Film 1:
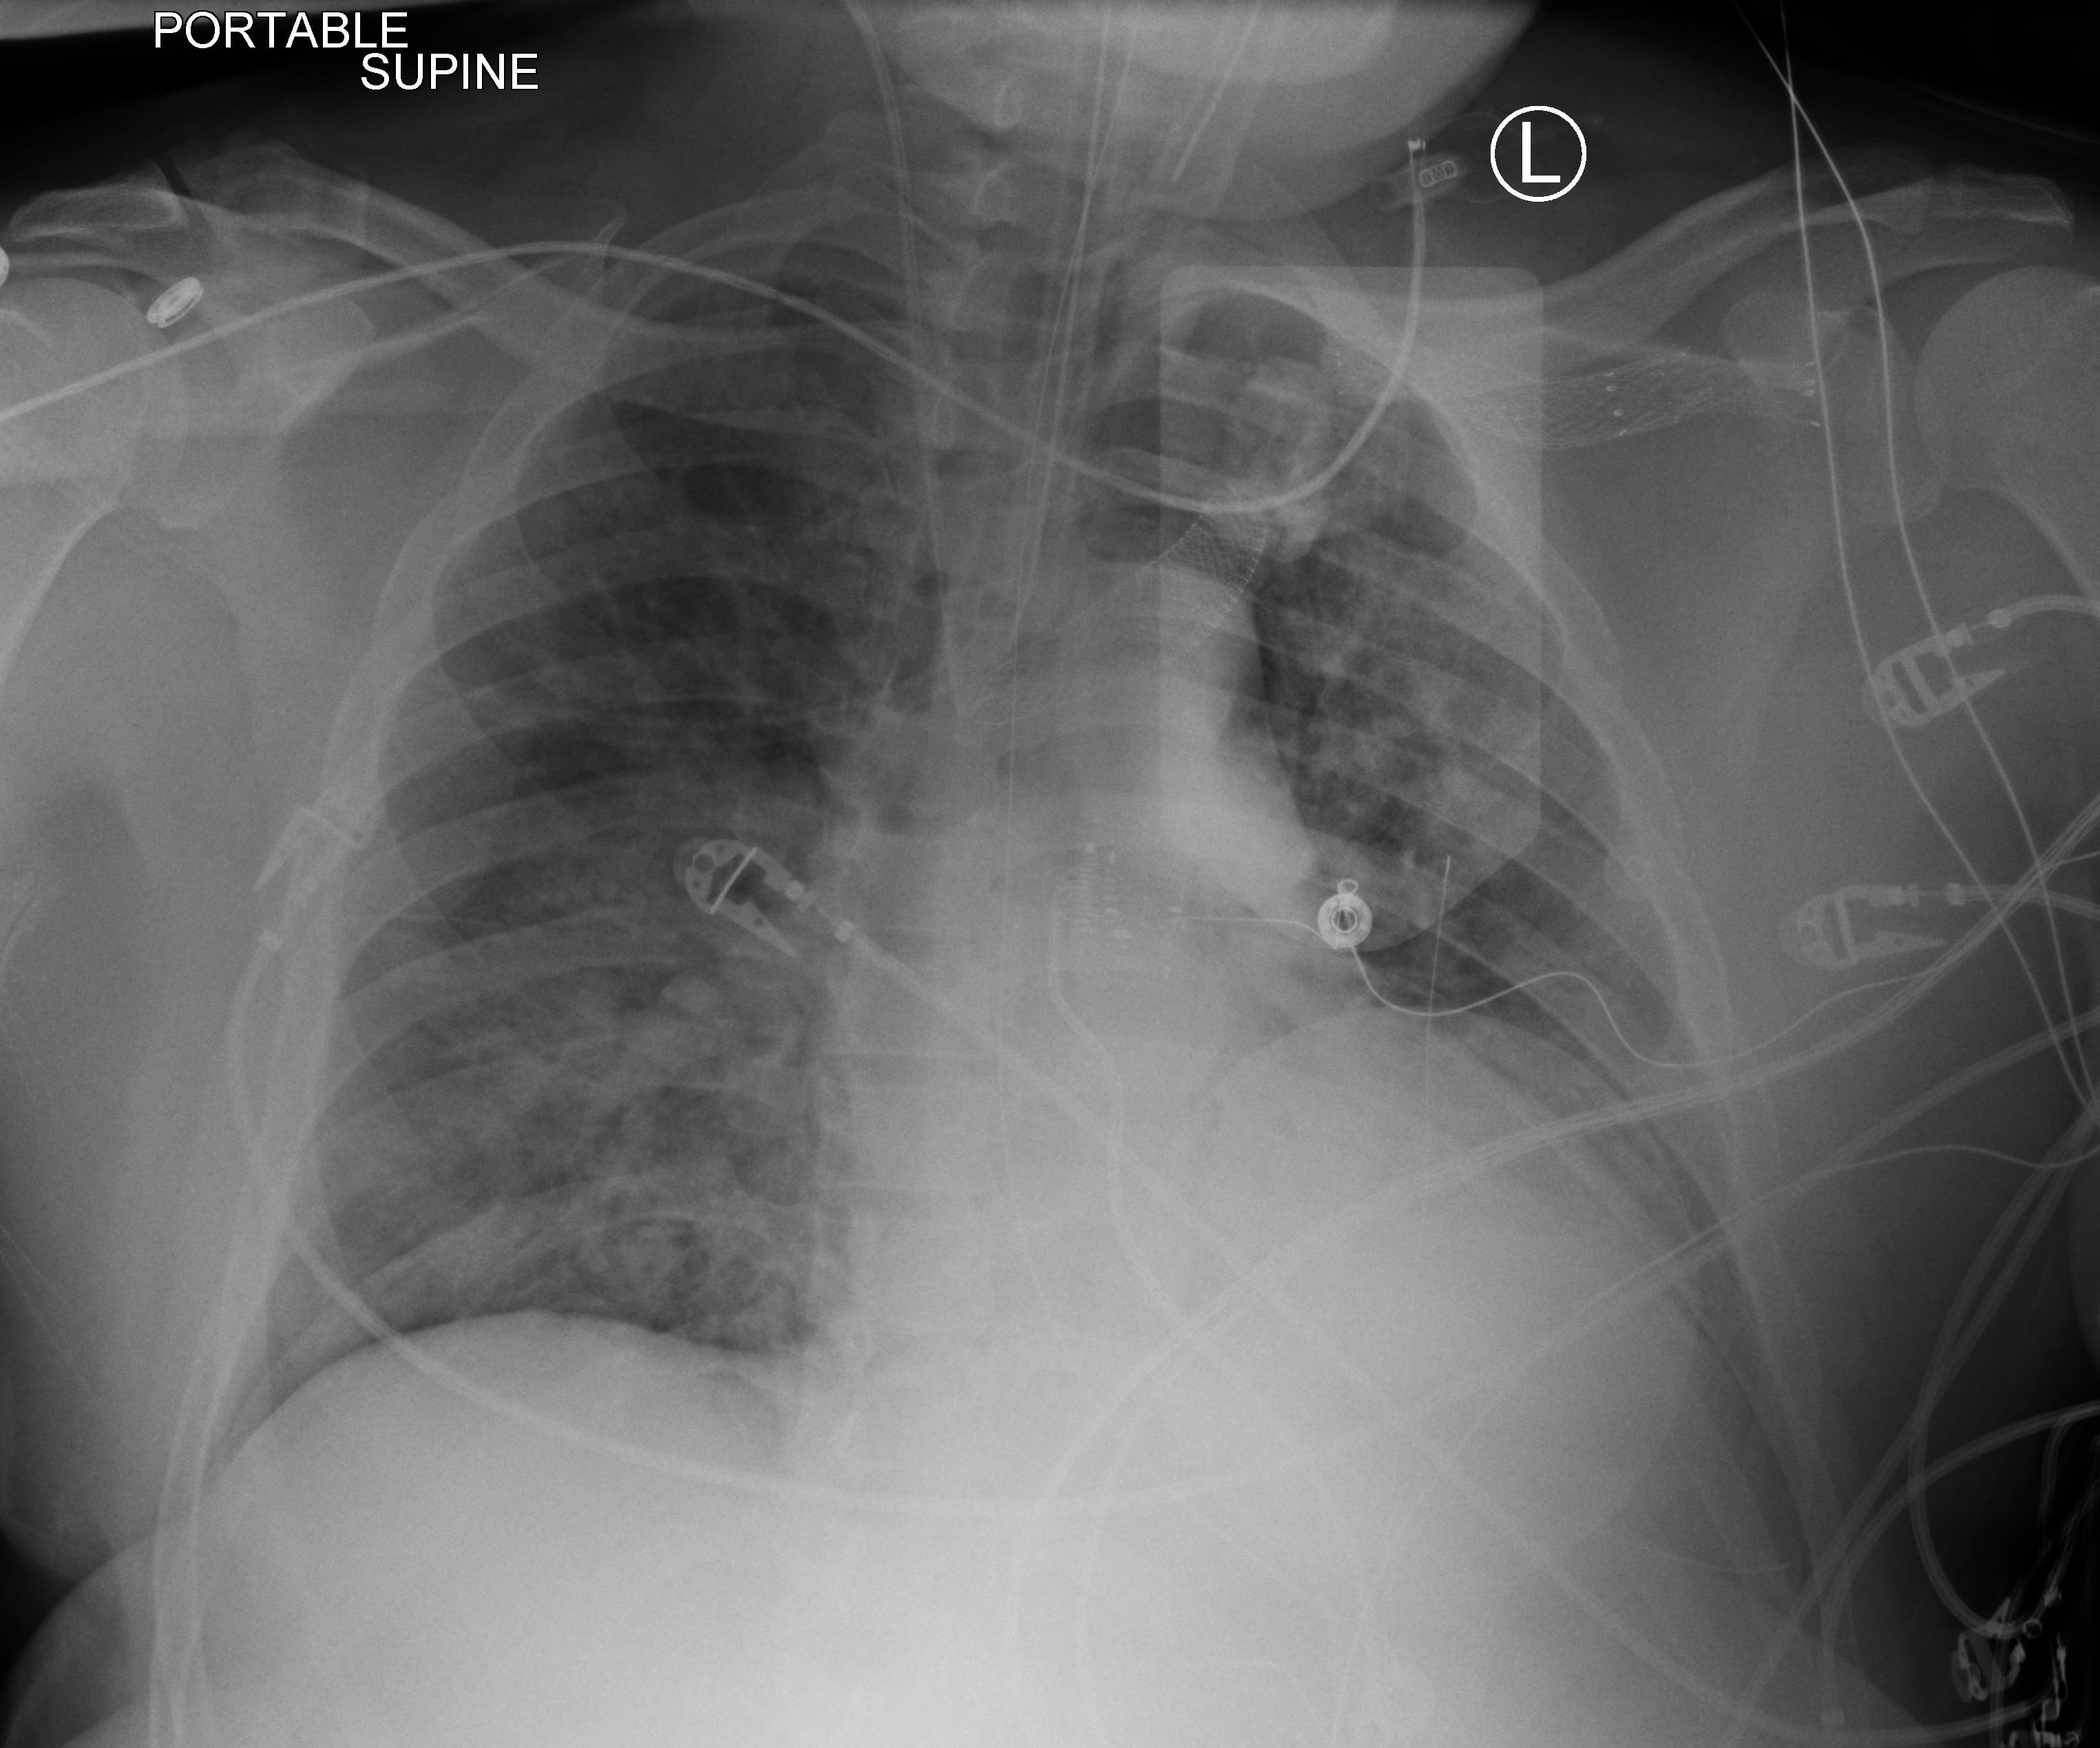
Frontal chest radiograph.
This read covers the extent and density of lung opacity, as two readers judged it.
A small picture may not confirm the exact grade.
Right lung: mixed opacity, mostly ground-glass, involving 51–100% (readers differ). Left lung: mixed opacity, mostly ground-glass, involving over 75%.
Note: pacer pads over the left lung.
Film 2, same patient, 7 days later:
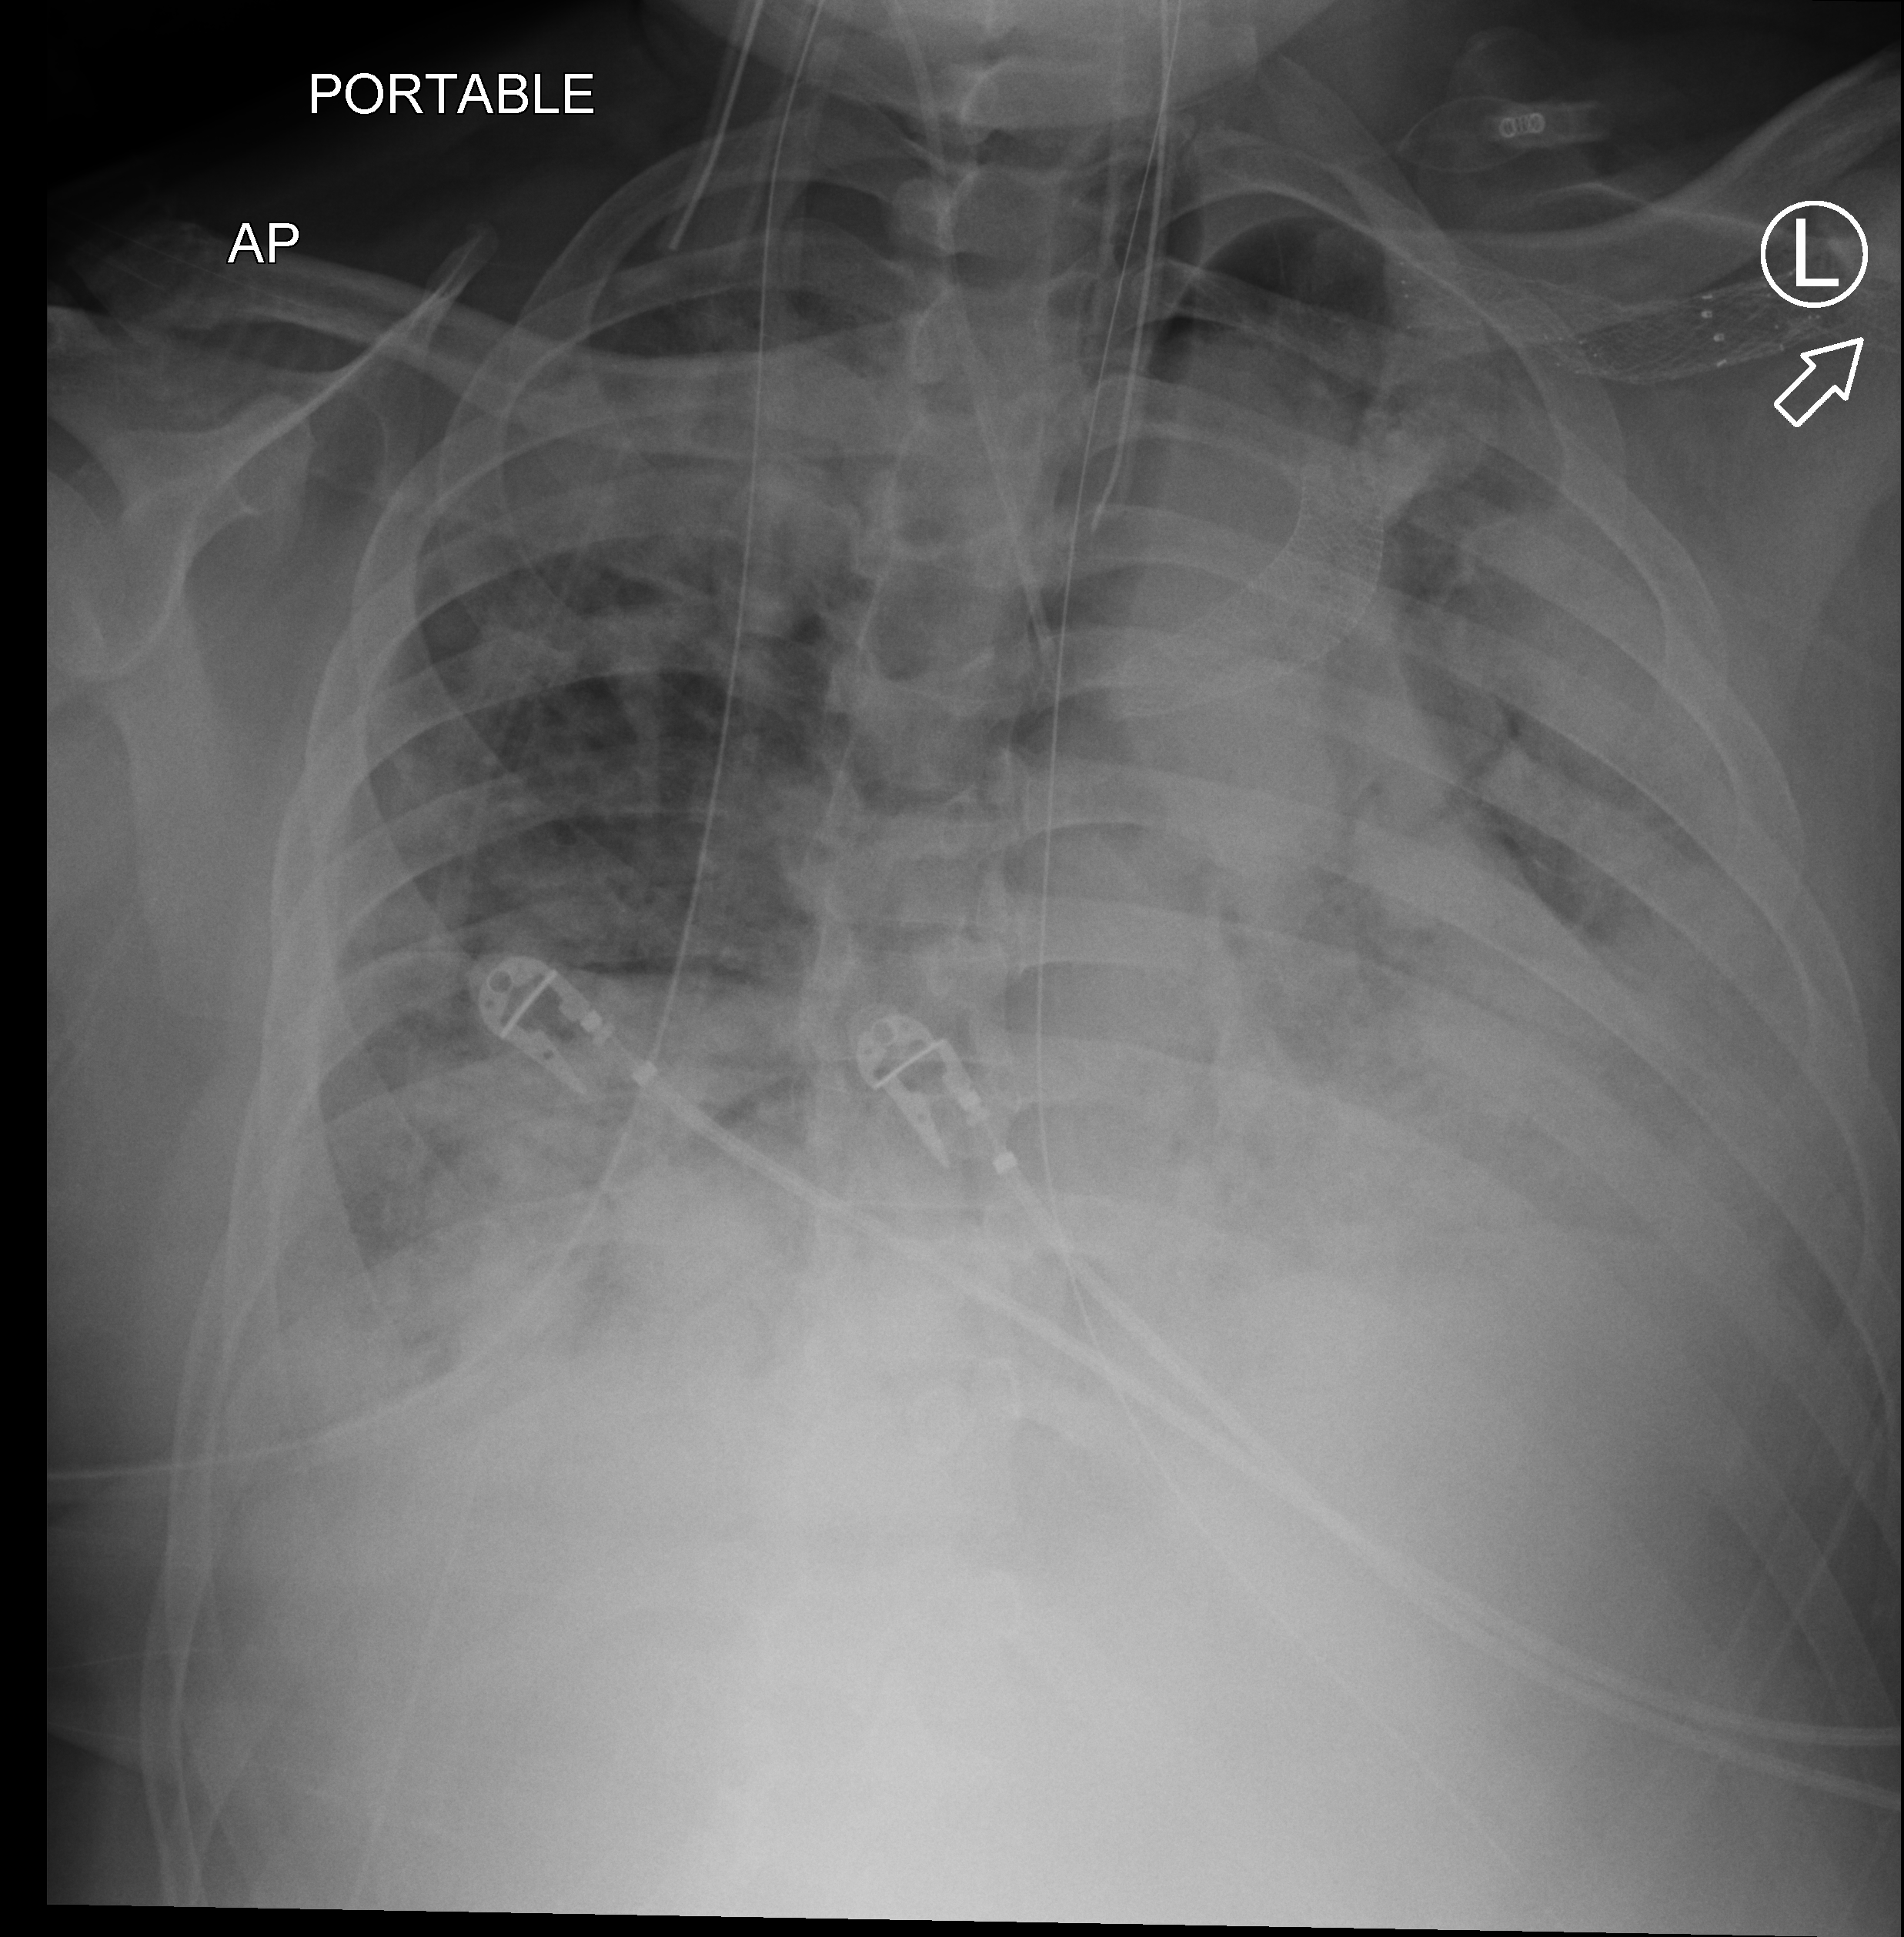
Right lung: mixed opacity, mostly ground-glass, involving over 75%. Left lung: mixed opacity, mostly consolidation, involving over 75%.
Mean total extent rose from 7.5 of 8 on the first film to 8 on the last.